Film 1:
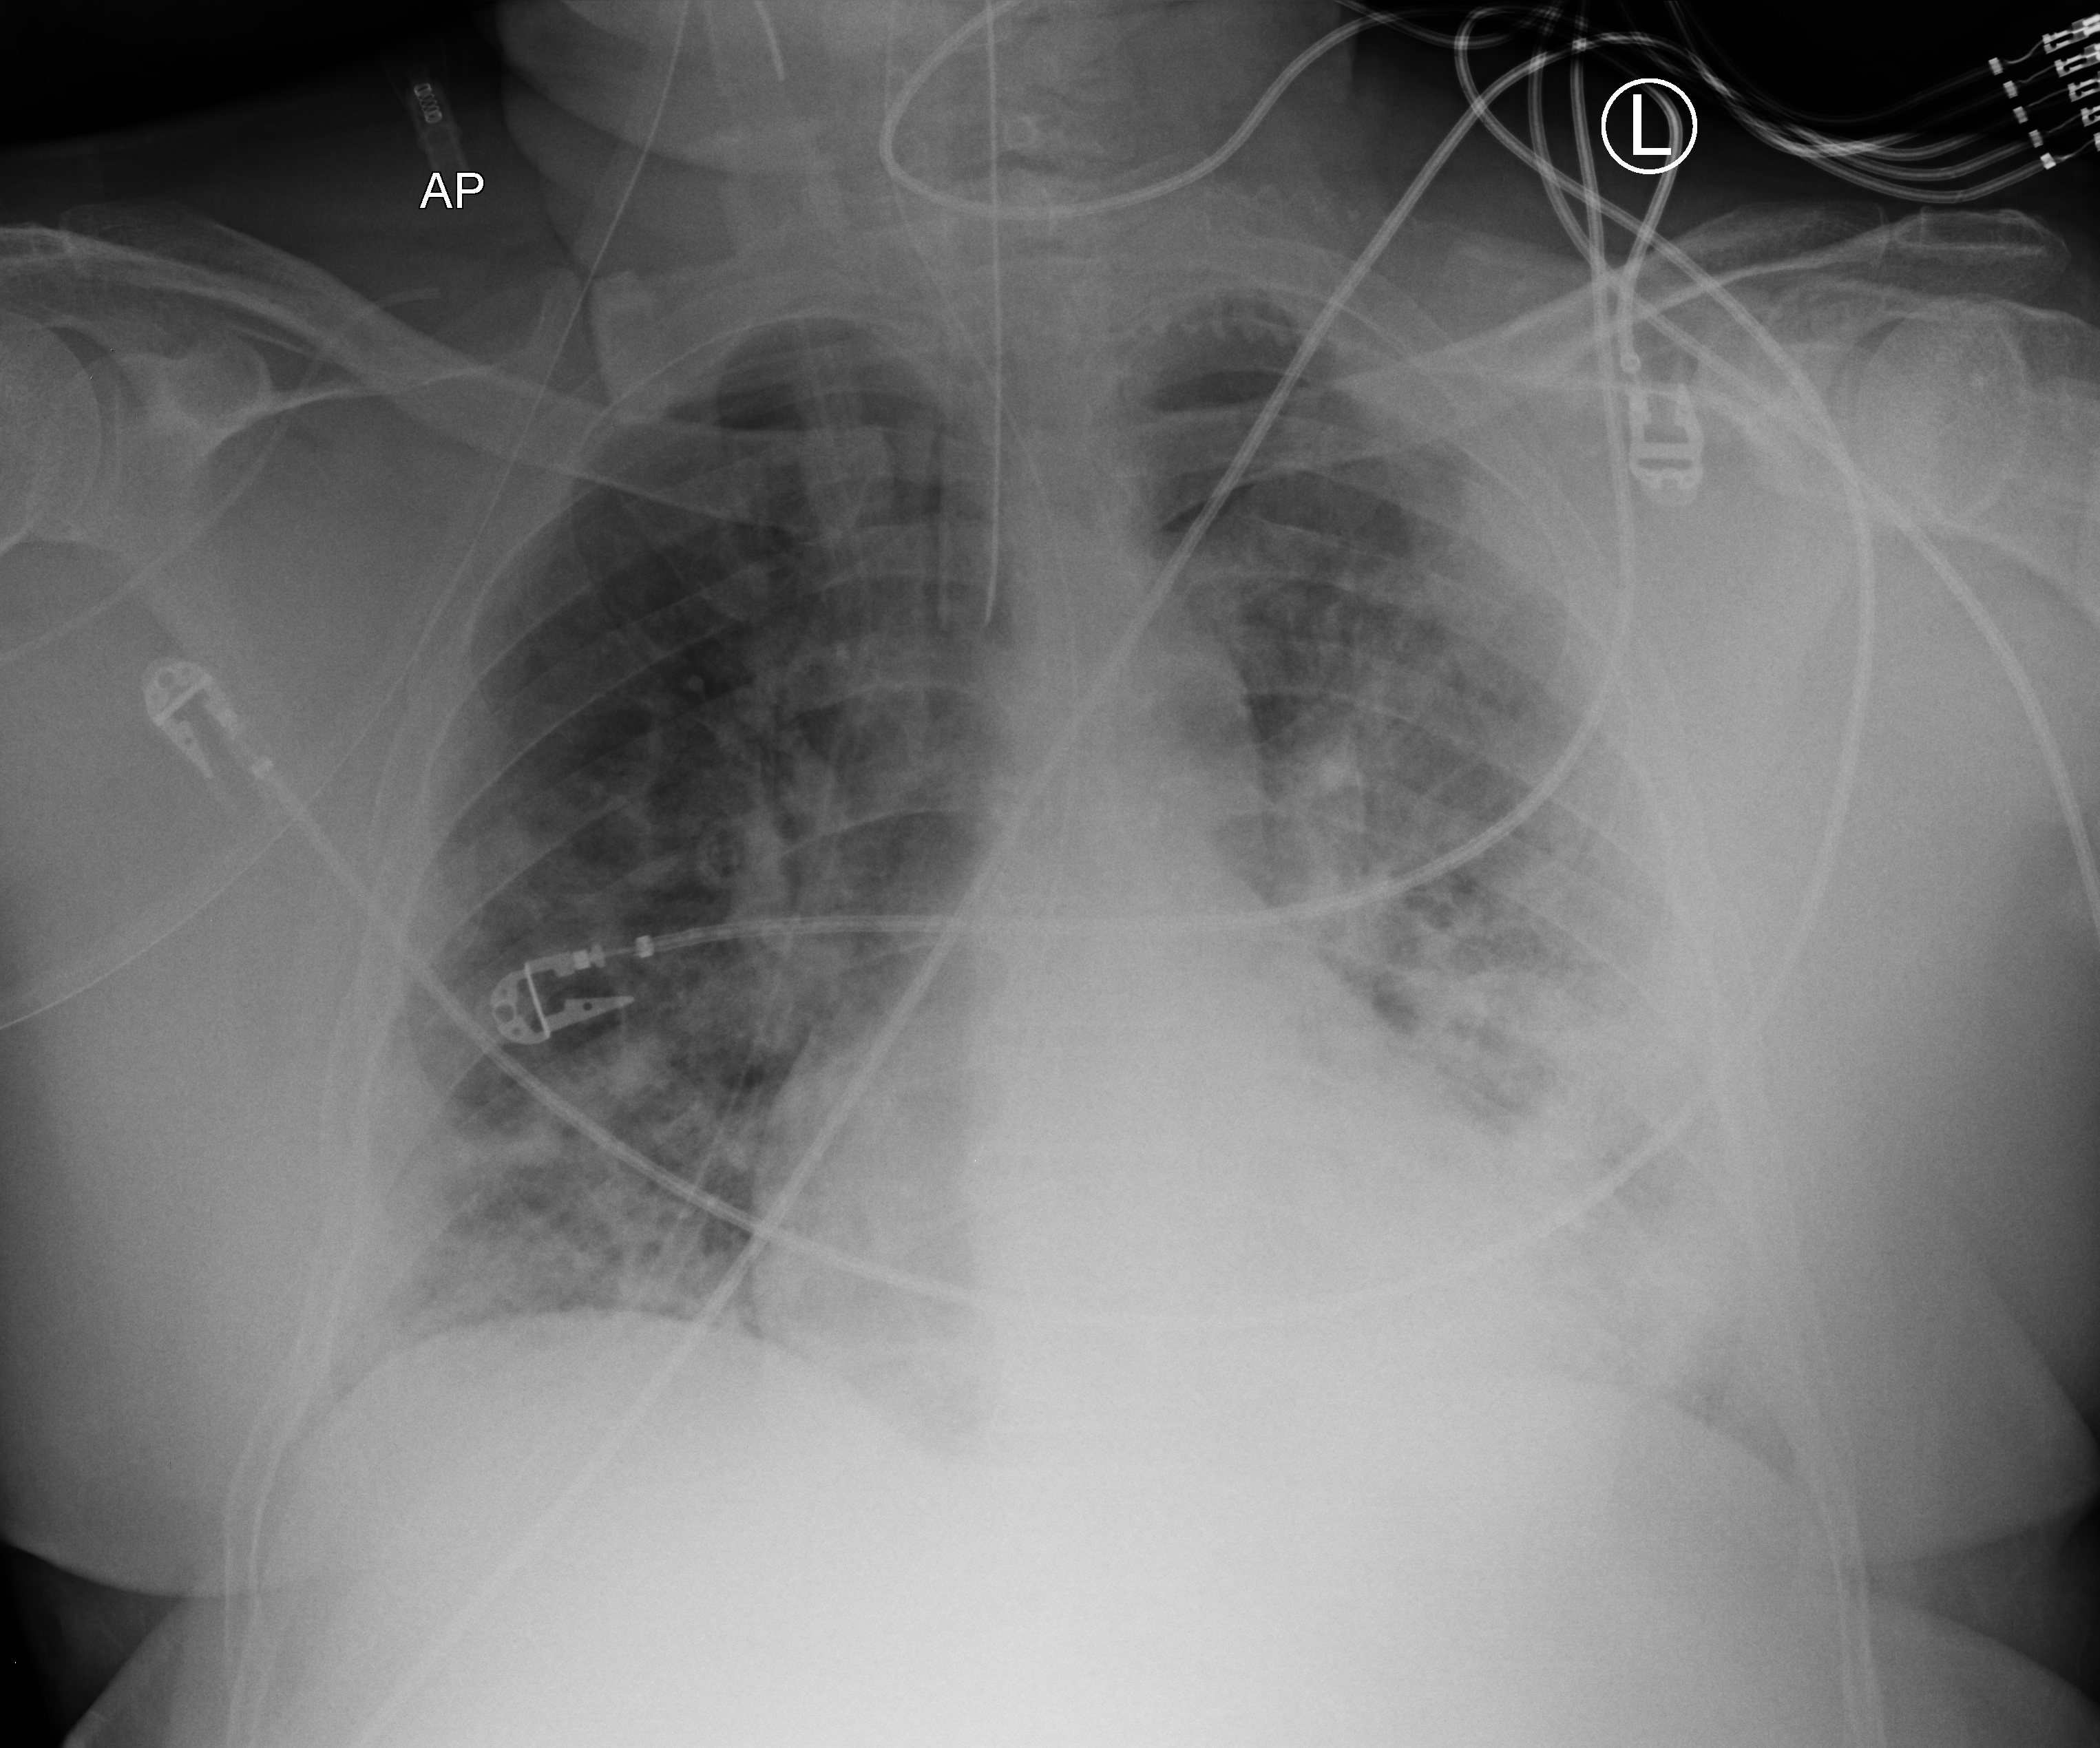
Chest X-ray, frontal view.
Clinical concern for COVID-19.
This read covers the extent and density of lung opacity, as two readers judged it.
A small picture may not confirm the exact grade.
Right lung: mixed opacity, mostly ground-glass, involving 51–100% (readers differ). Left lung: mixed opacity, mostly consolidation, involving over 75%.
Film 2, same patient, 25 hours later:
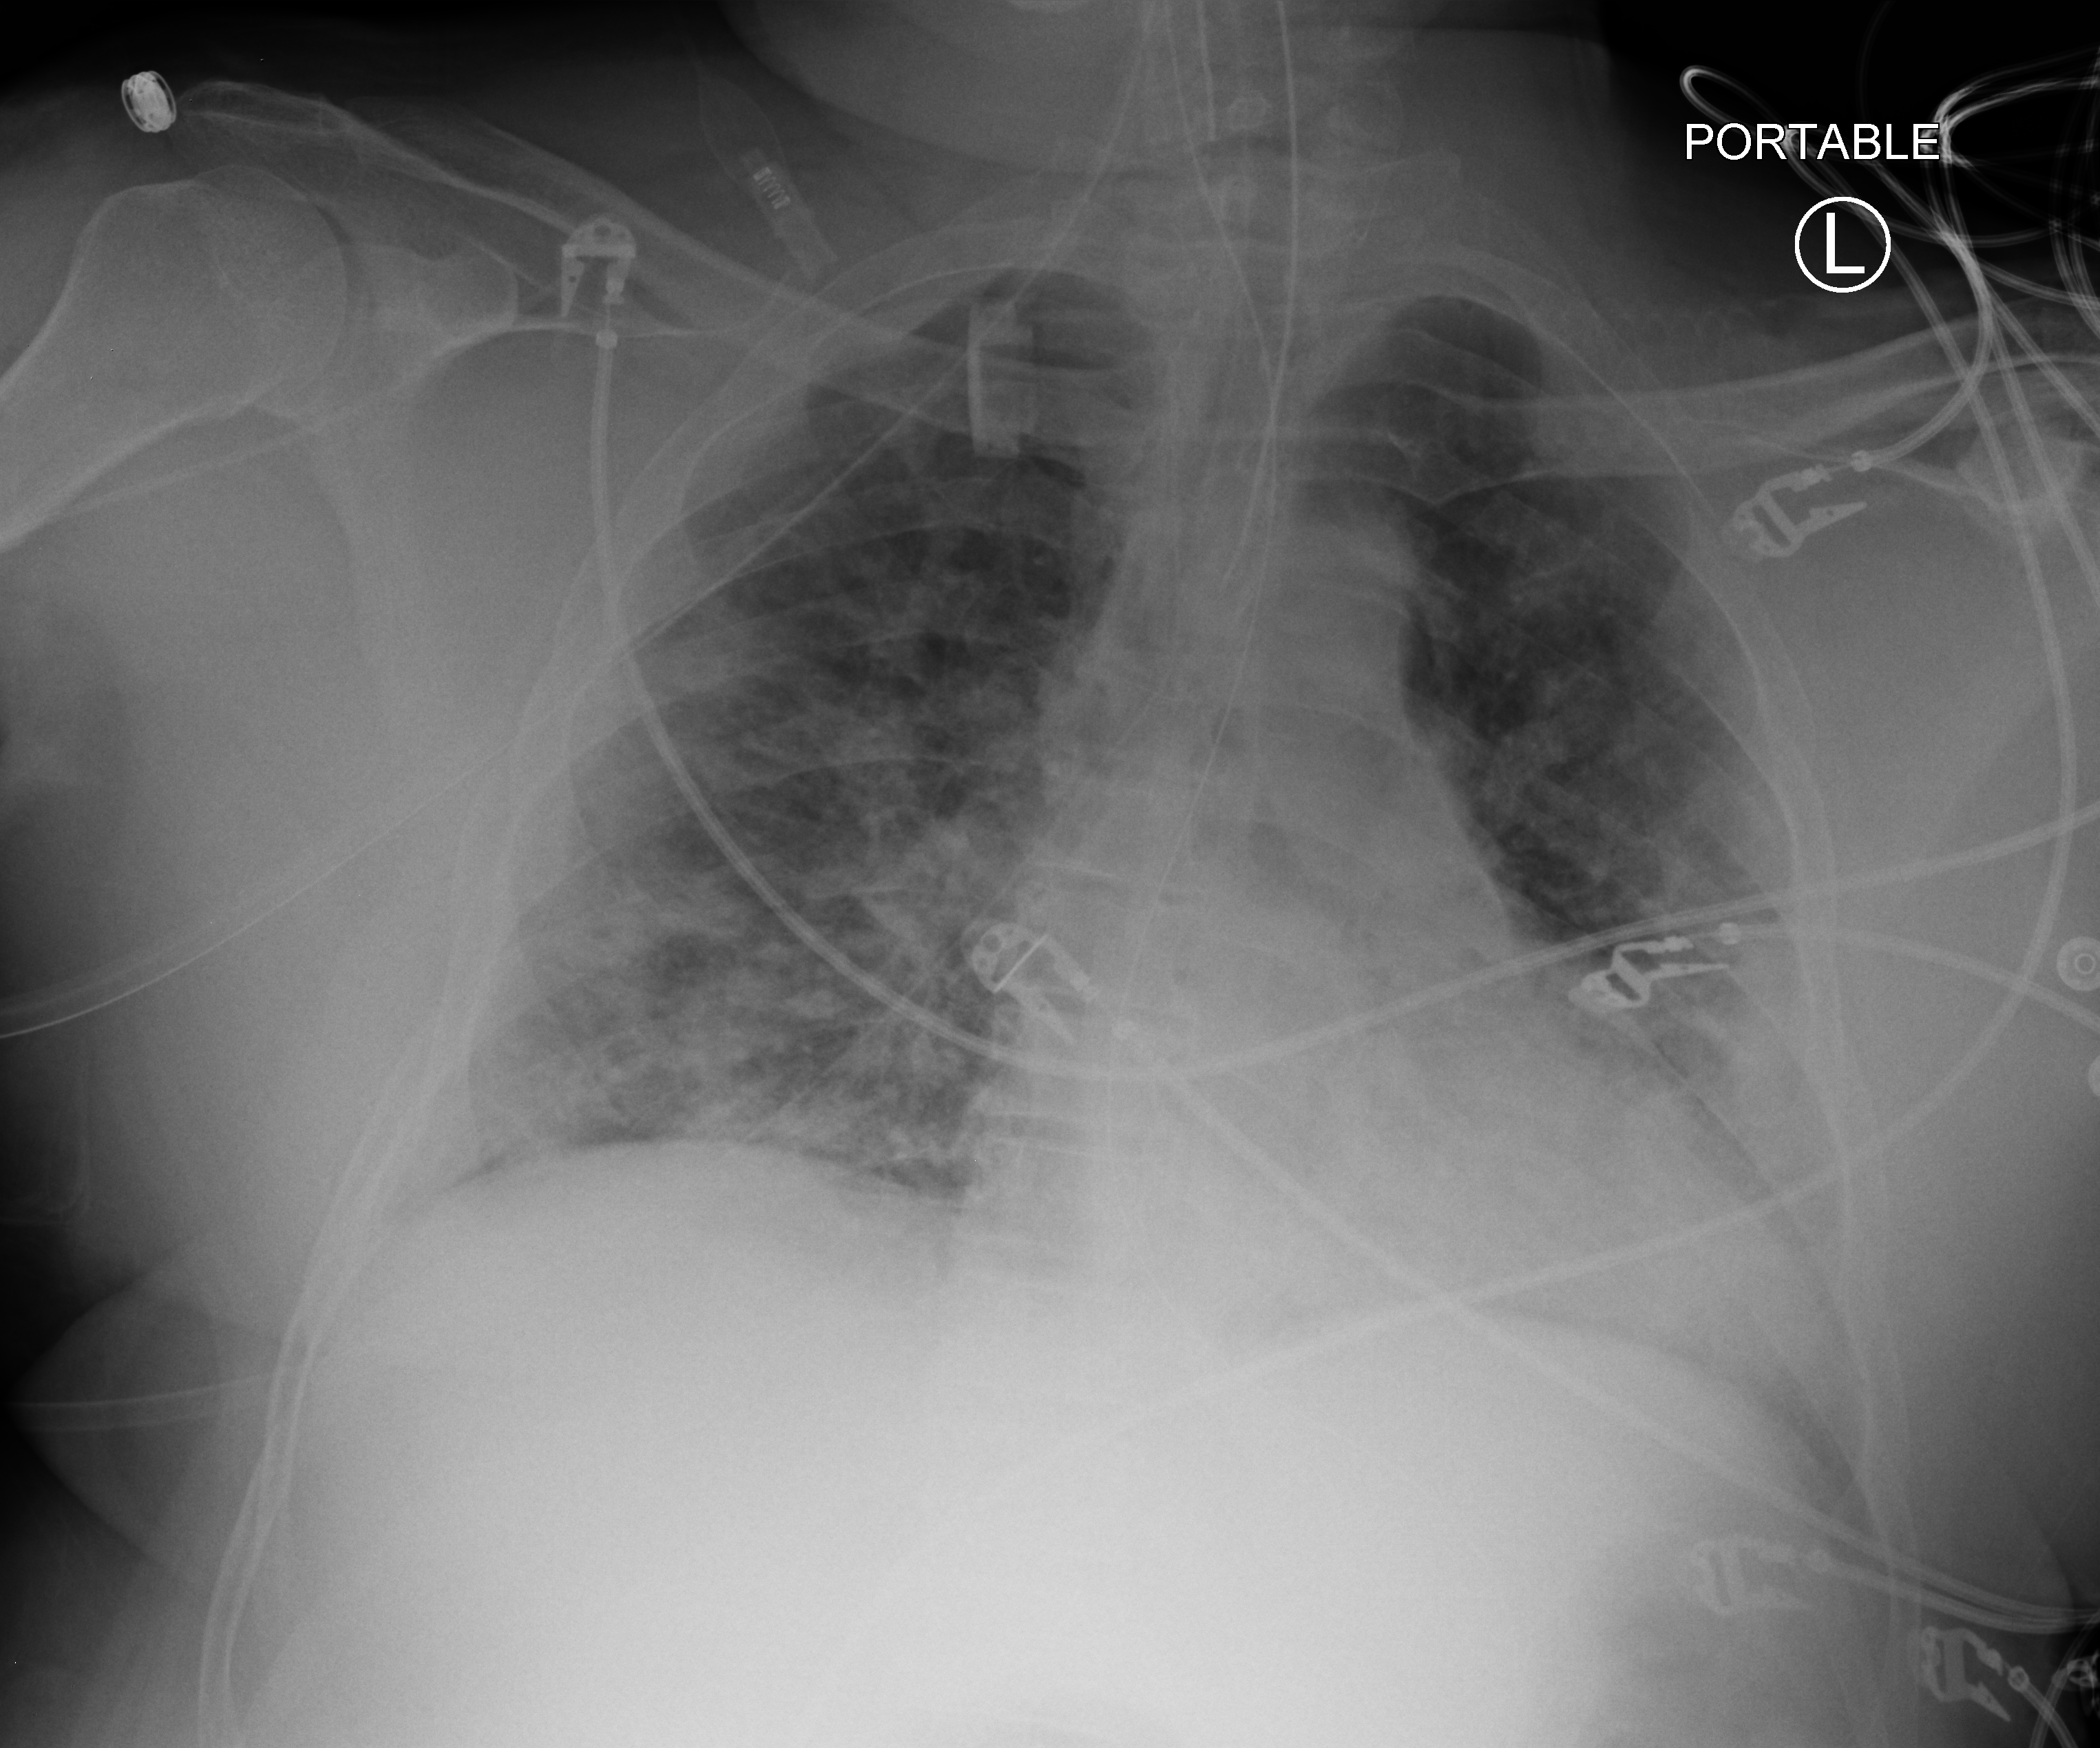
Right lung: mixed opacity, mostly ground-glass, involving 51–100% (readers differ). Left lung: mixed opacity, mostly consolidation, involving 51–75%.
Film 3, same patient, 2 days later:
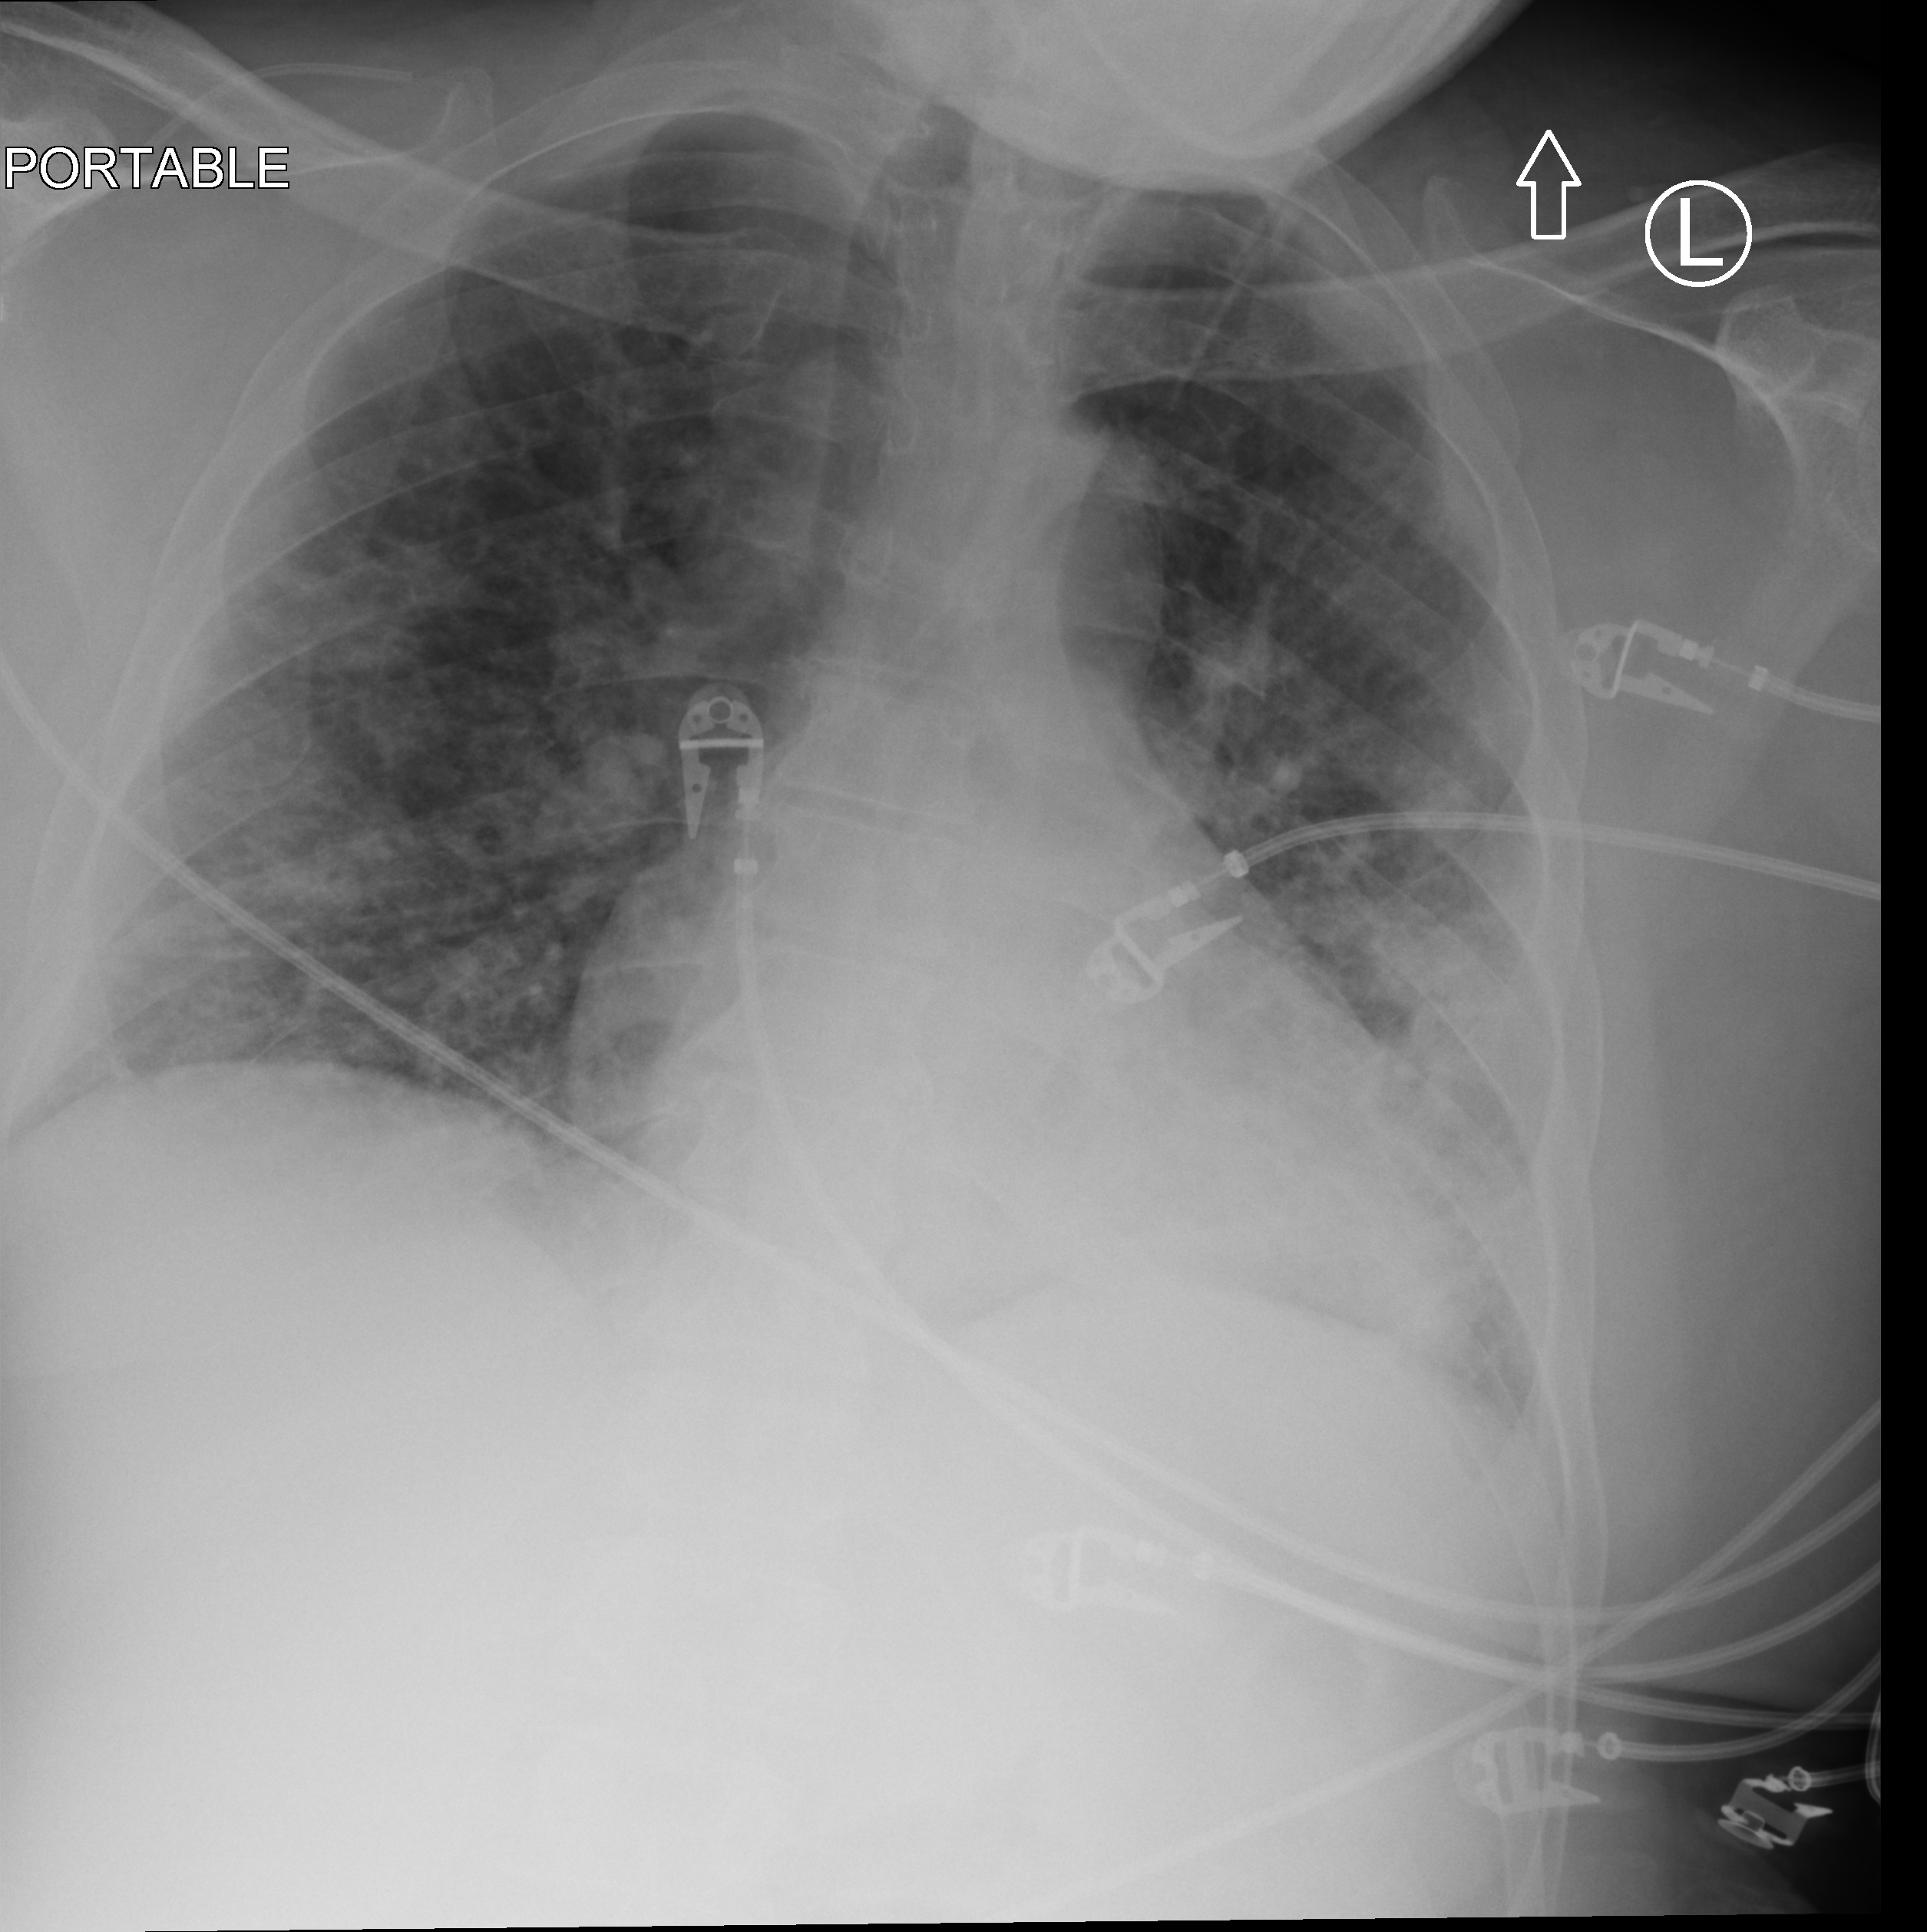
Right lung: mixed opacity, mostly ground-glass, involving 25–75% (readers differ). Left lung: mixed opacity, mostly consolidation, involving 51–75%.
From the first film to the last, mean total extent fell from 7.5 to 5.5 of 8.